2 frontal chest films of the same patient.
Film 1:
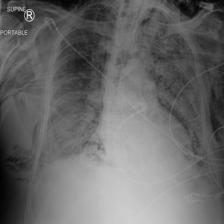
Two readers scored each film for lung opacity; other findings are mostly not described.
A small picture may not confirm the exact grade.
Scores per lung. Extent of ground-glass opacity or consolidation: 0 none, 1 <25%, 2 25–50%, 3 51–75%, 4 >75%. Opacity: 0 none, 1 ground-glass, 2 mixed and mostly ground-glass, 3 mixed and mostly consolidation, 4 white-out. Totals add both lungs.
{"reads": [{"right_extent": 3, "right_opacity": 2, "left_extent": 4, "left_opacity": 3}, {"right_extent": 4, "right_opacity": 2, "left_extent": 4, "left_opacity": 3}]}
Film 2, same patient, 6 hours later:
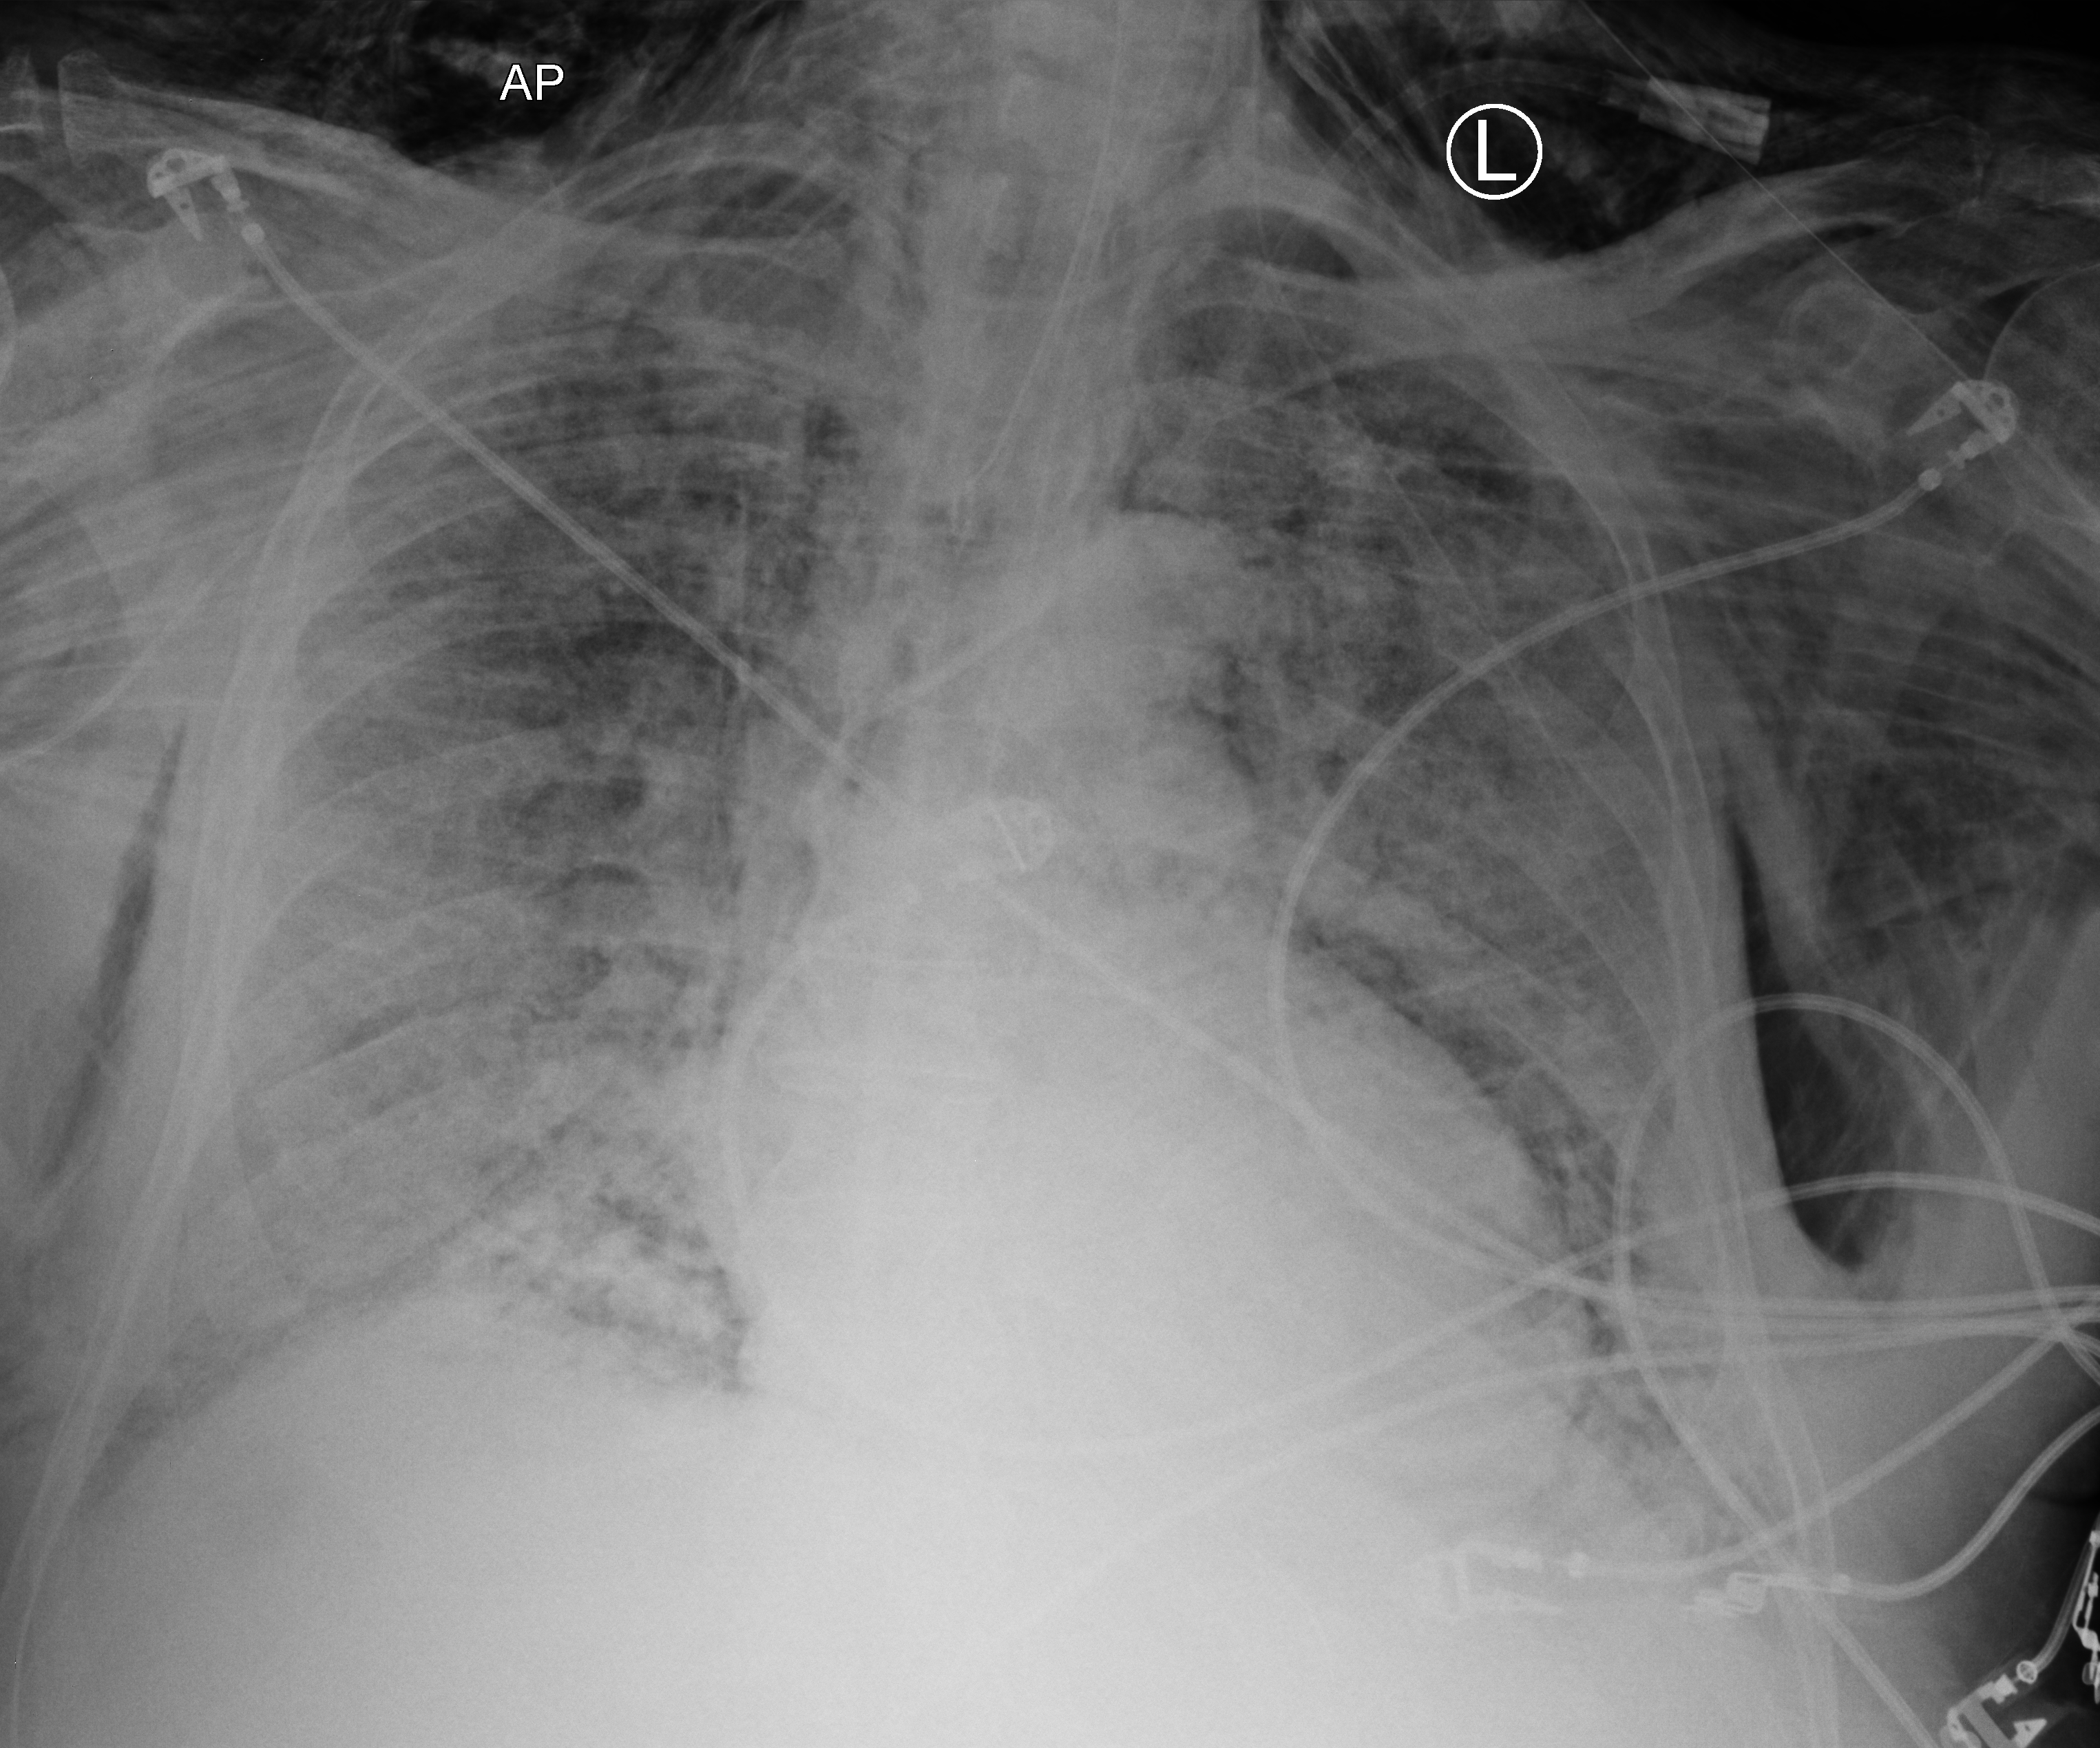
{"reads": [{"right_extent": 4, "right_opacity": 3, "left_extent": 4, "left_opacity": 3}, {"right_extent": 4, "right_opacity": 3, "left_extent": 4, "left_opacity": 3}]}
From the first film to the last, mean total extent rose from 7.5 to 8 of 8.